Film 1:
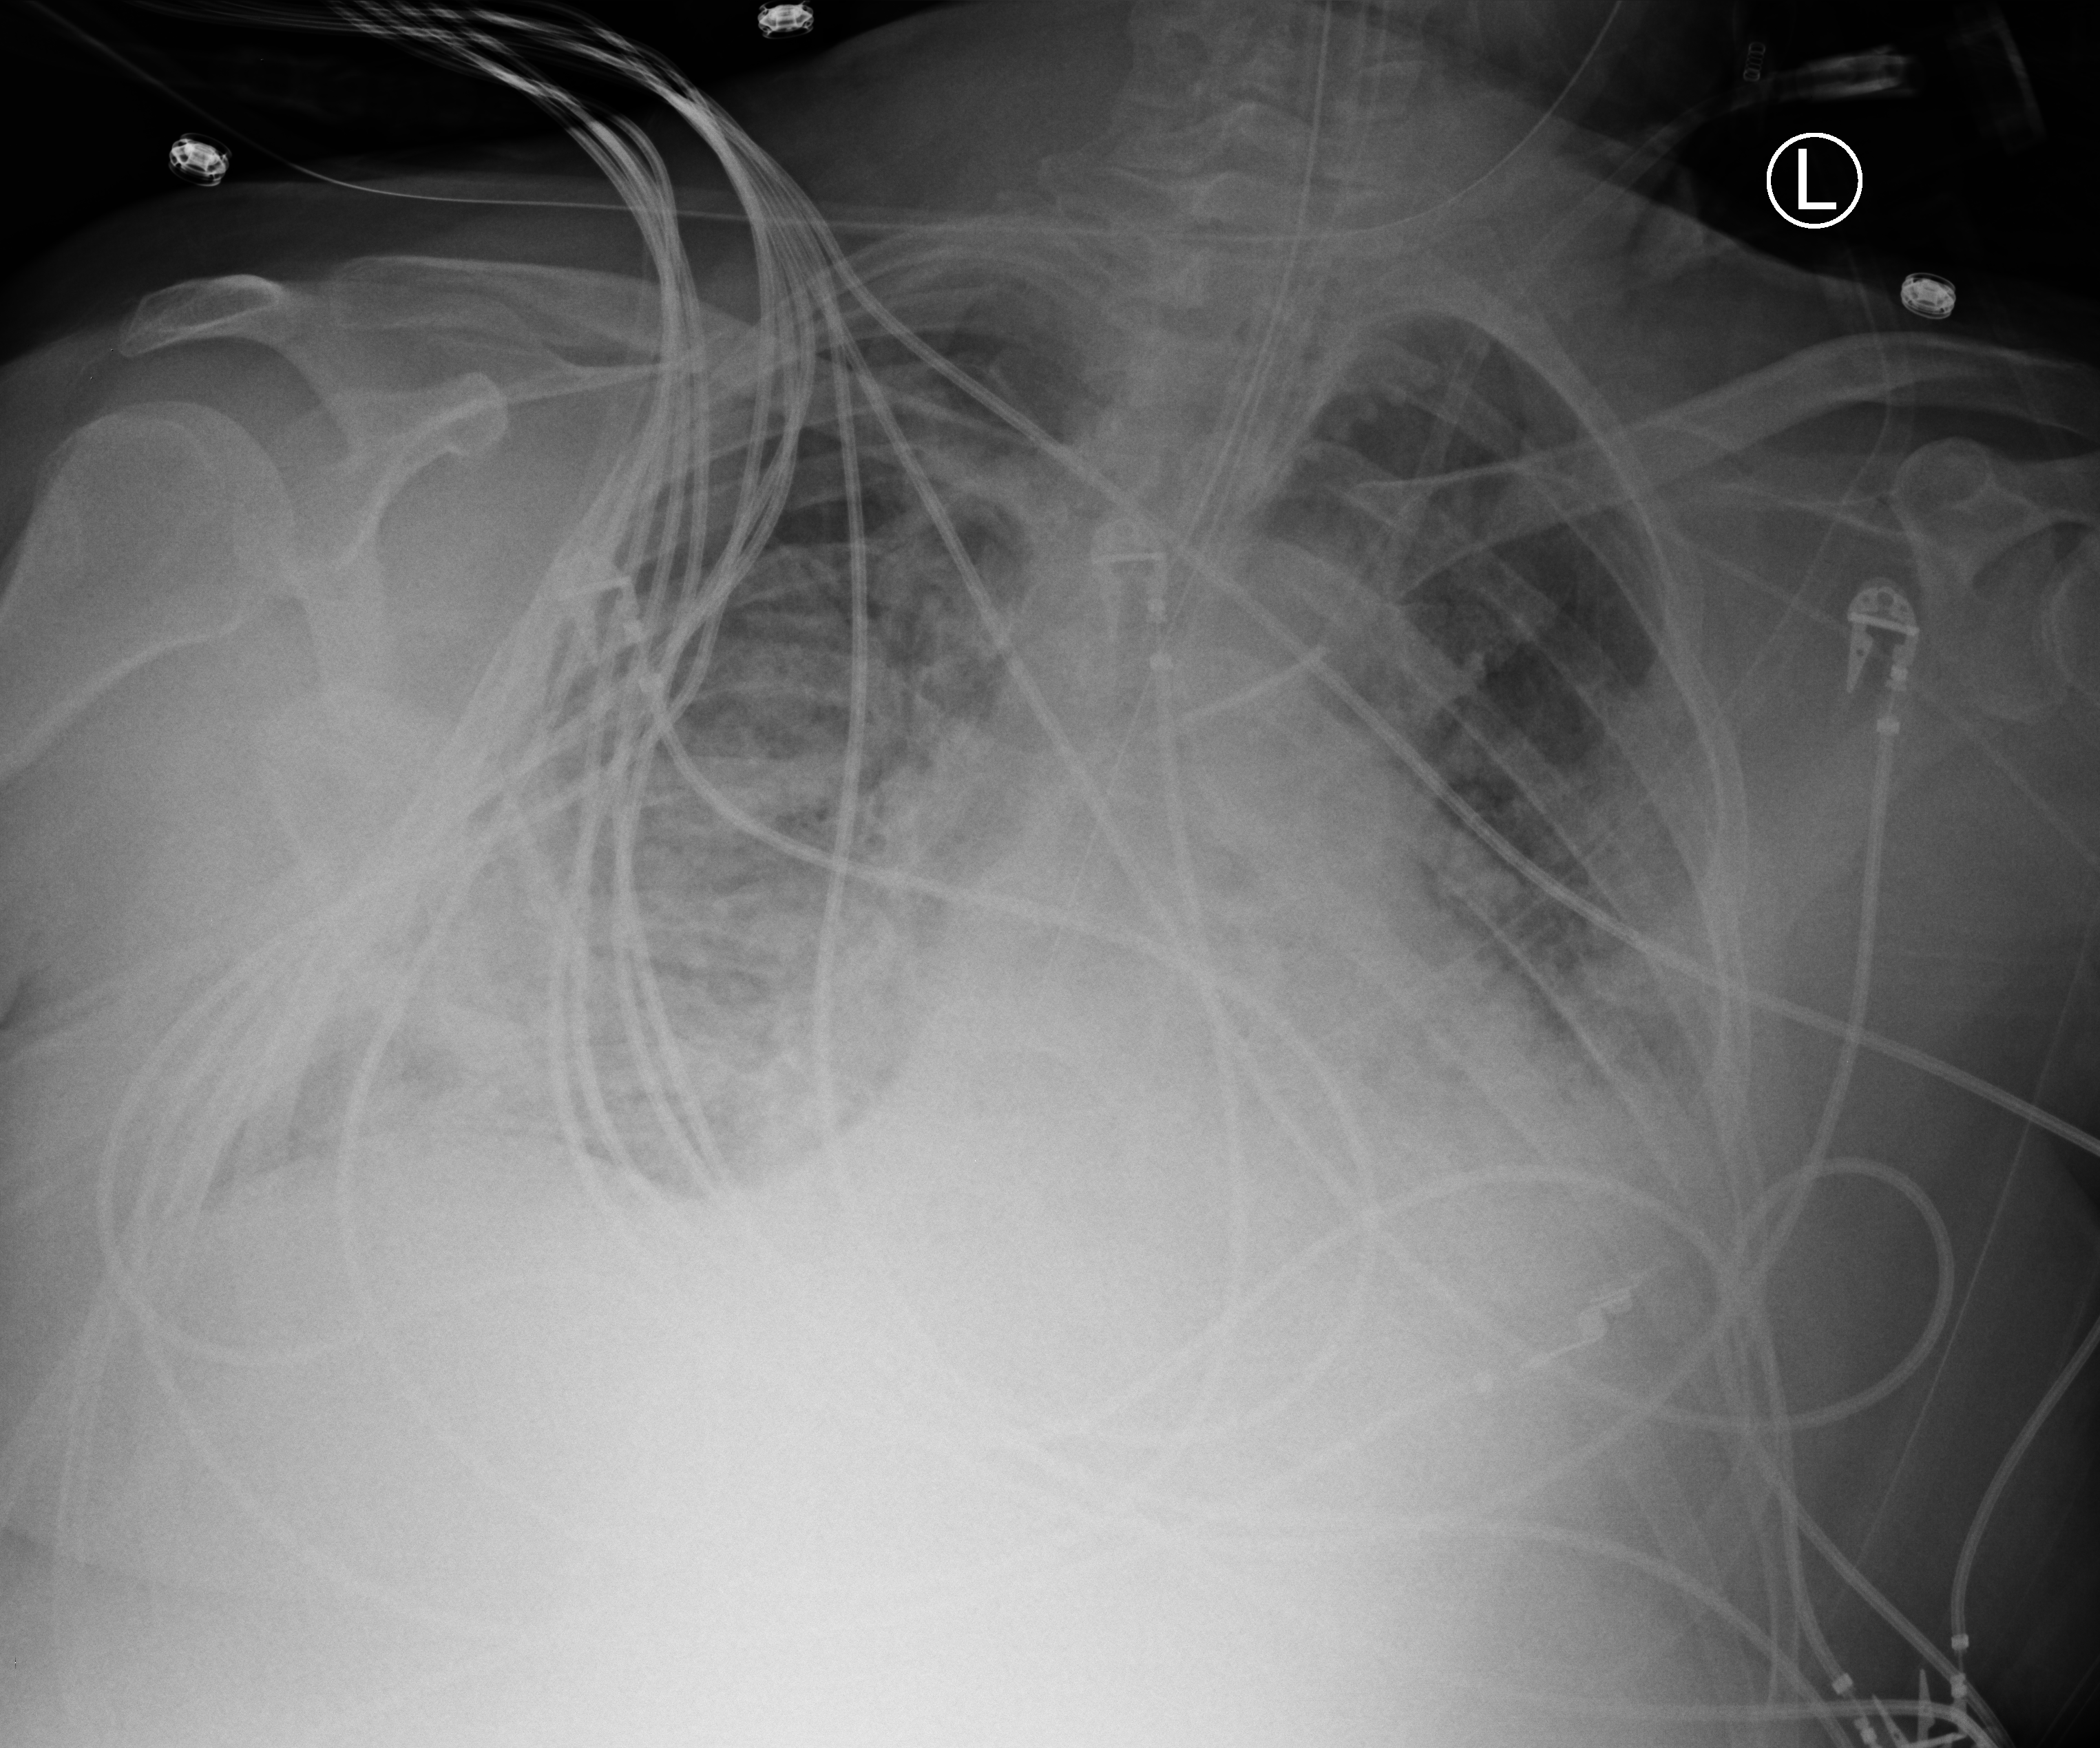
Chest X-ray, frontal view.
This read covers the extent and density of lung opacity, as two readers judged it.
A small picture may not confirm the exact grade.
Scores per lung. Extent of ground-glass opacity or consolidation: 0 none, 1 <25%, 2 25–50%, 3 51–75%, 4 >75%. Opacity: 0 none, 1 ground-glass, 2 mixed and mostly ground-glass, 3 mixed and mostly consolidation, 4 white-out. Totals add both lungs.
Reader 1: extent right 4, left 3 (total 7); opacity right 3, left 3 (total 6).
Reader 2: extent right 3, left 3 (total 6); opacity right 3, left 3 (total 6).
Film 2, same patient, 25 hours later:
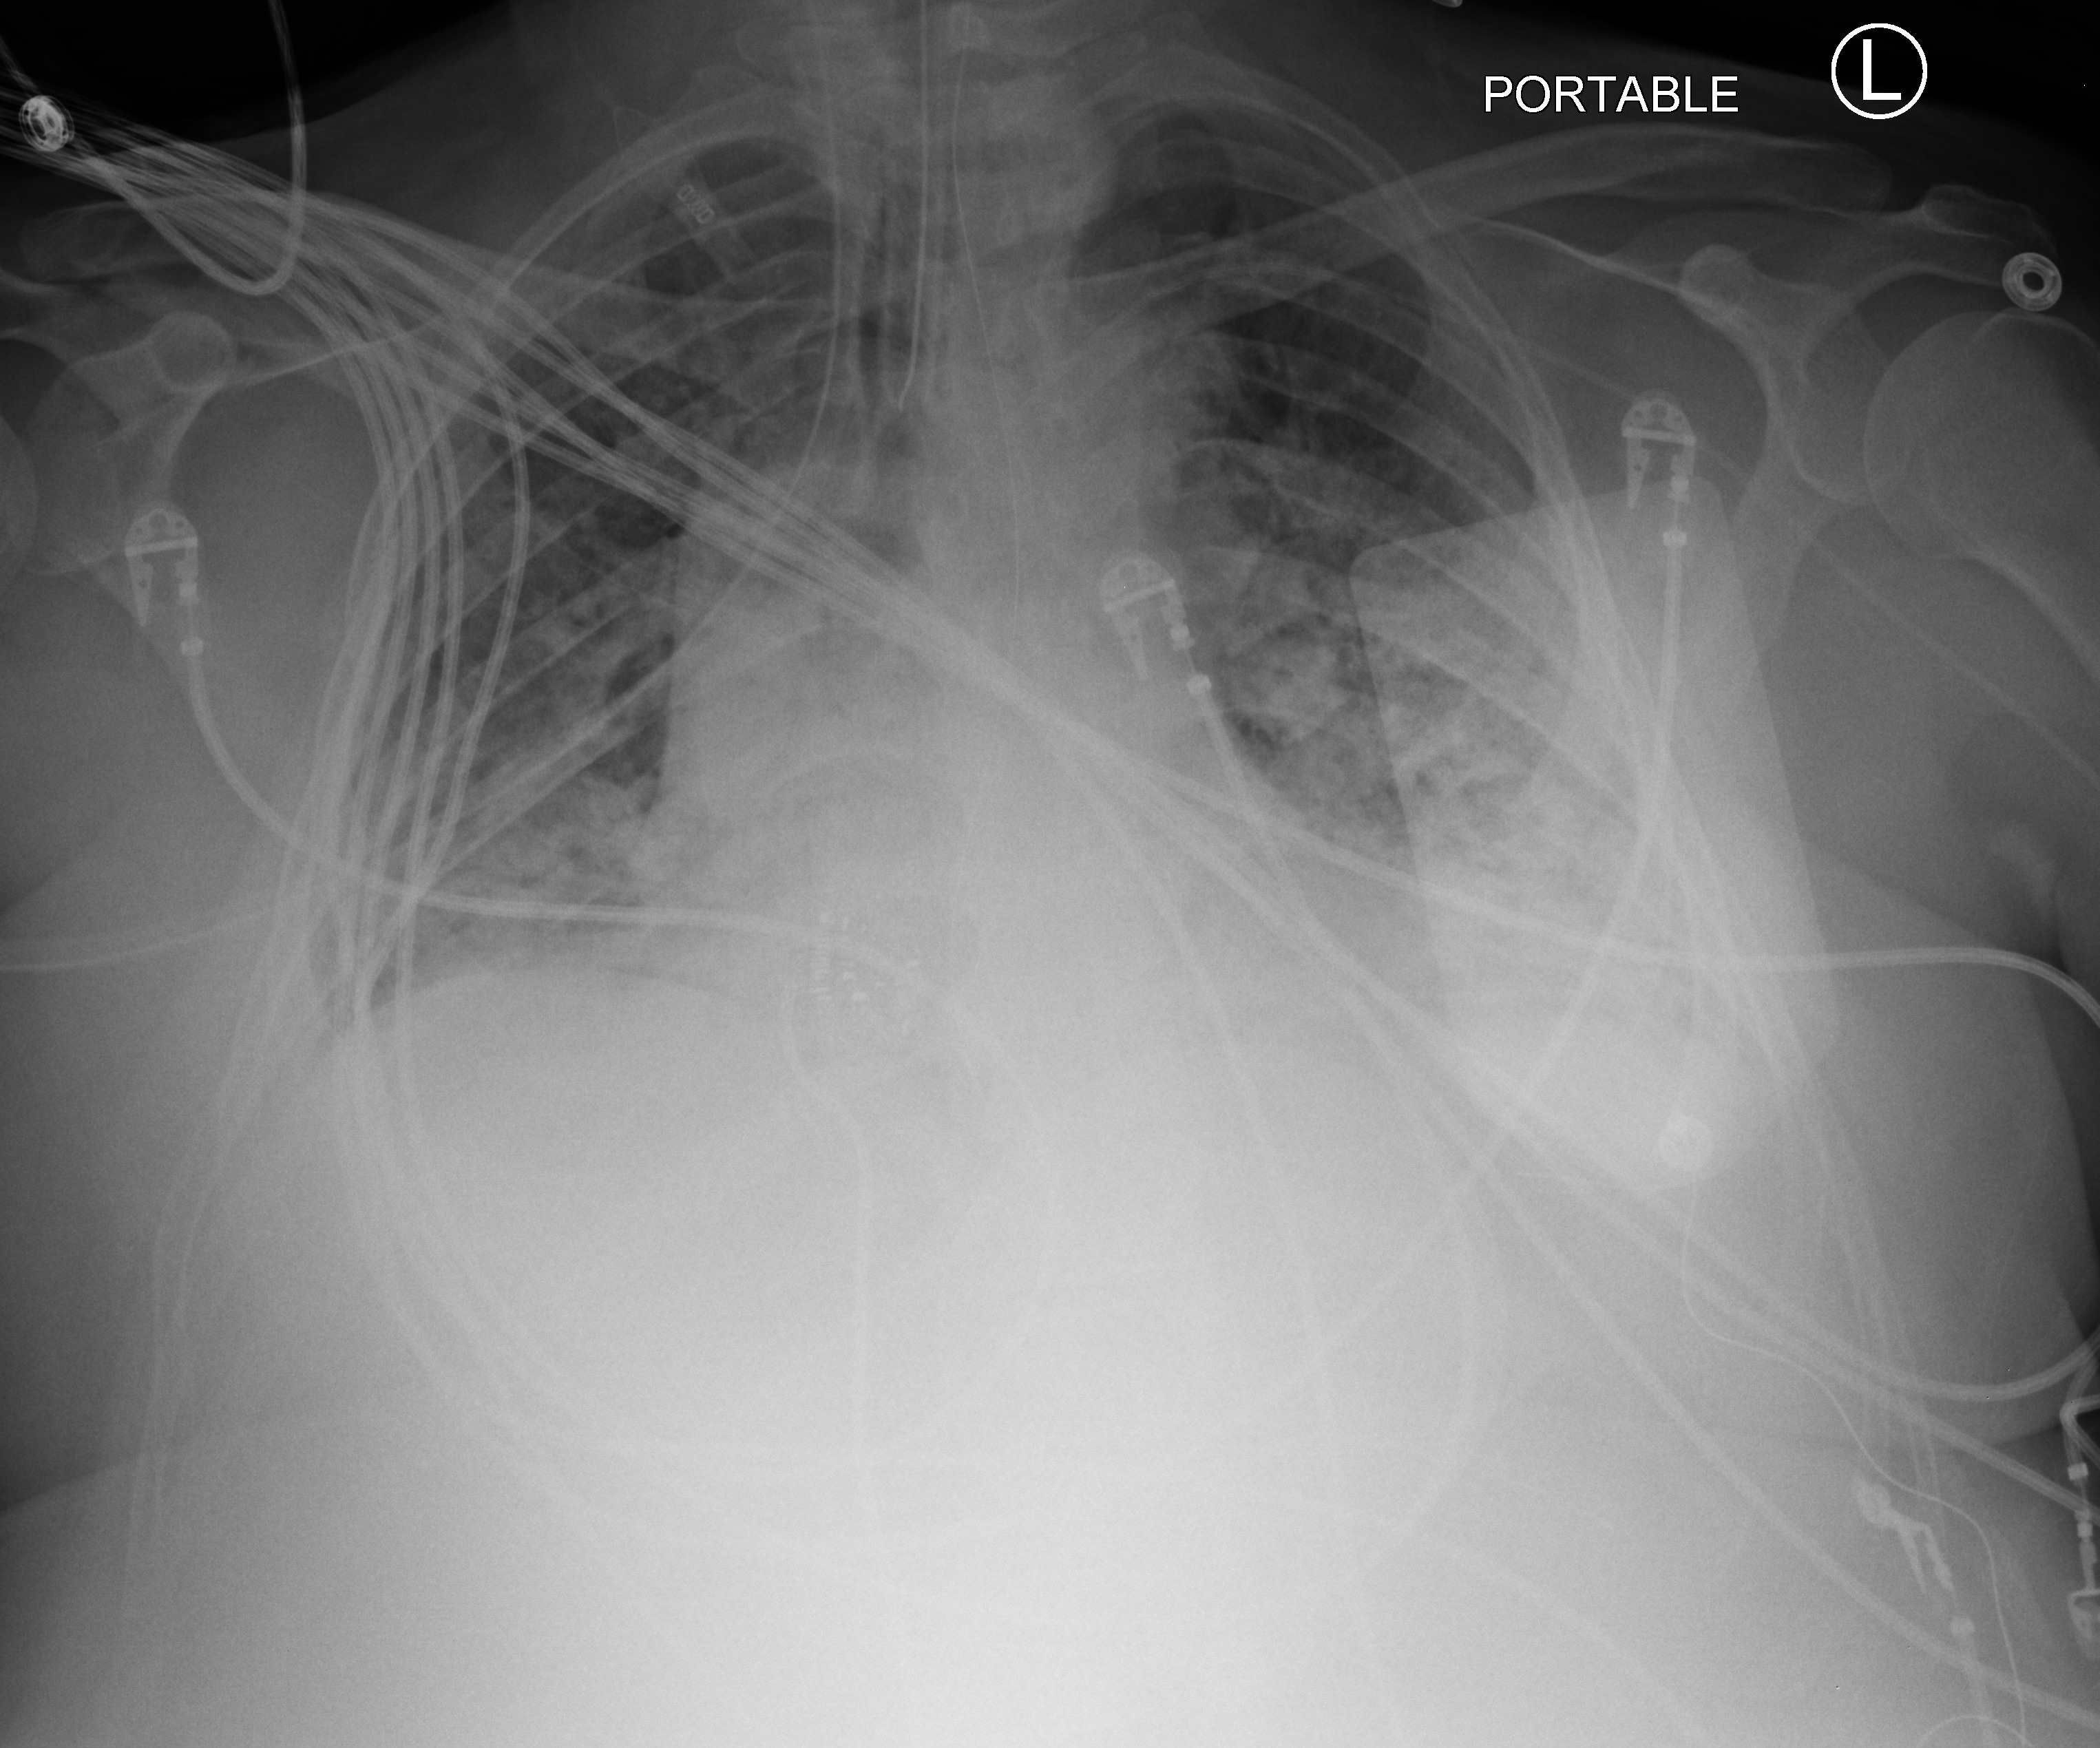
Reader 1: extent right 3, left 3 (total 6); opacity right 1, left 1 (total 2).
Reader 2: extent right 3, left 3 (total 6); opacity right 2, left 2 (total 4).
Note: rotated film.
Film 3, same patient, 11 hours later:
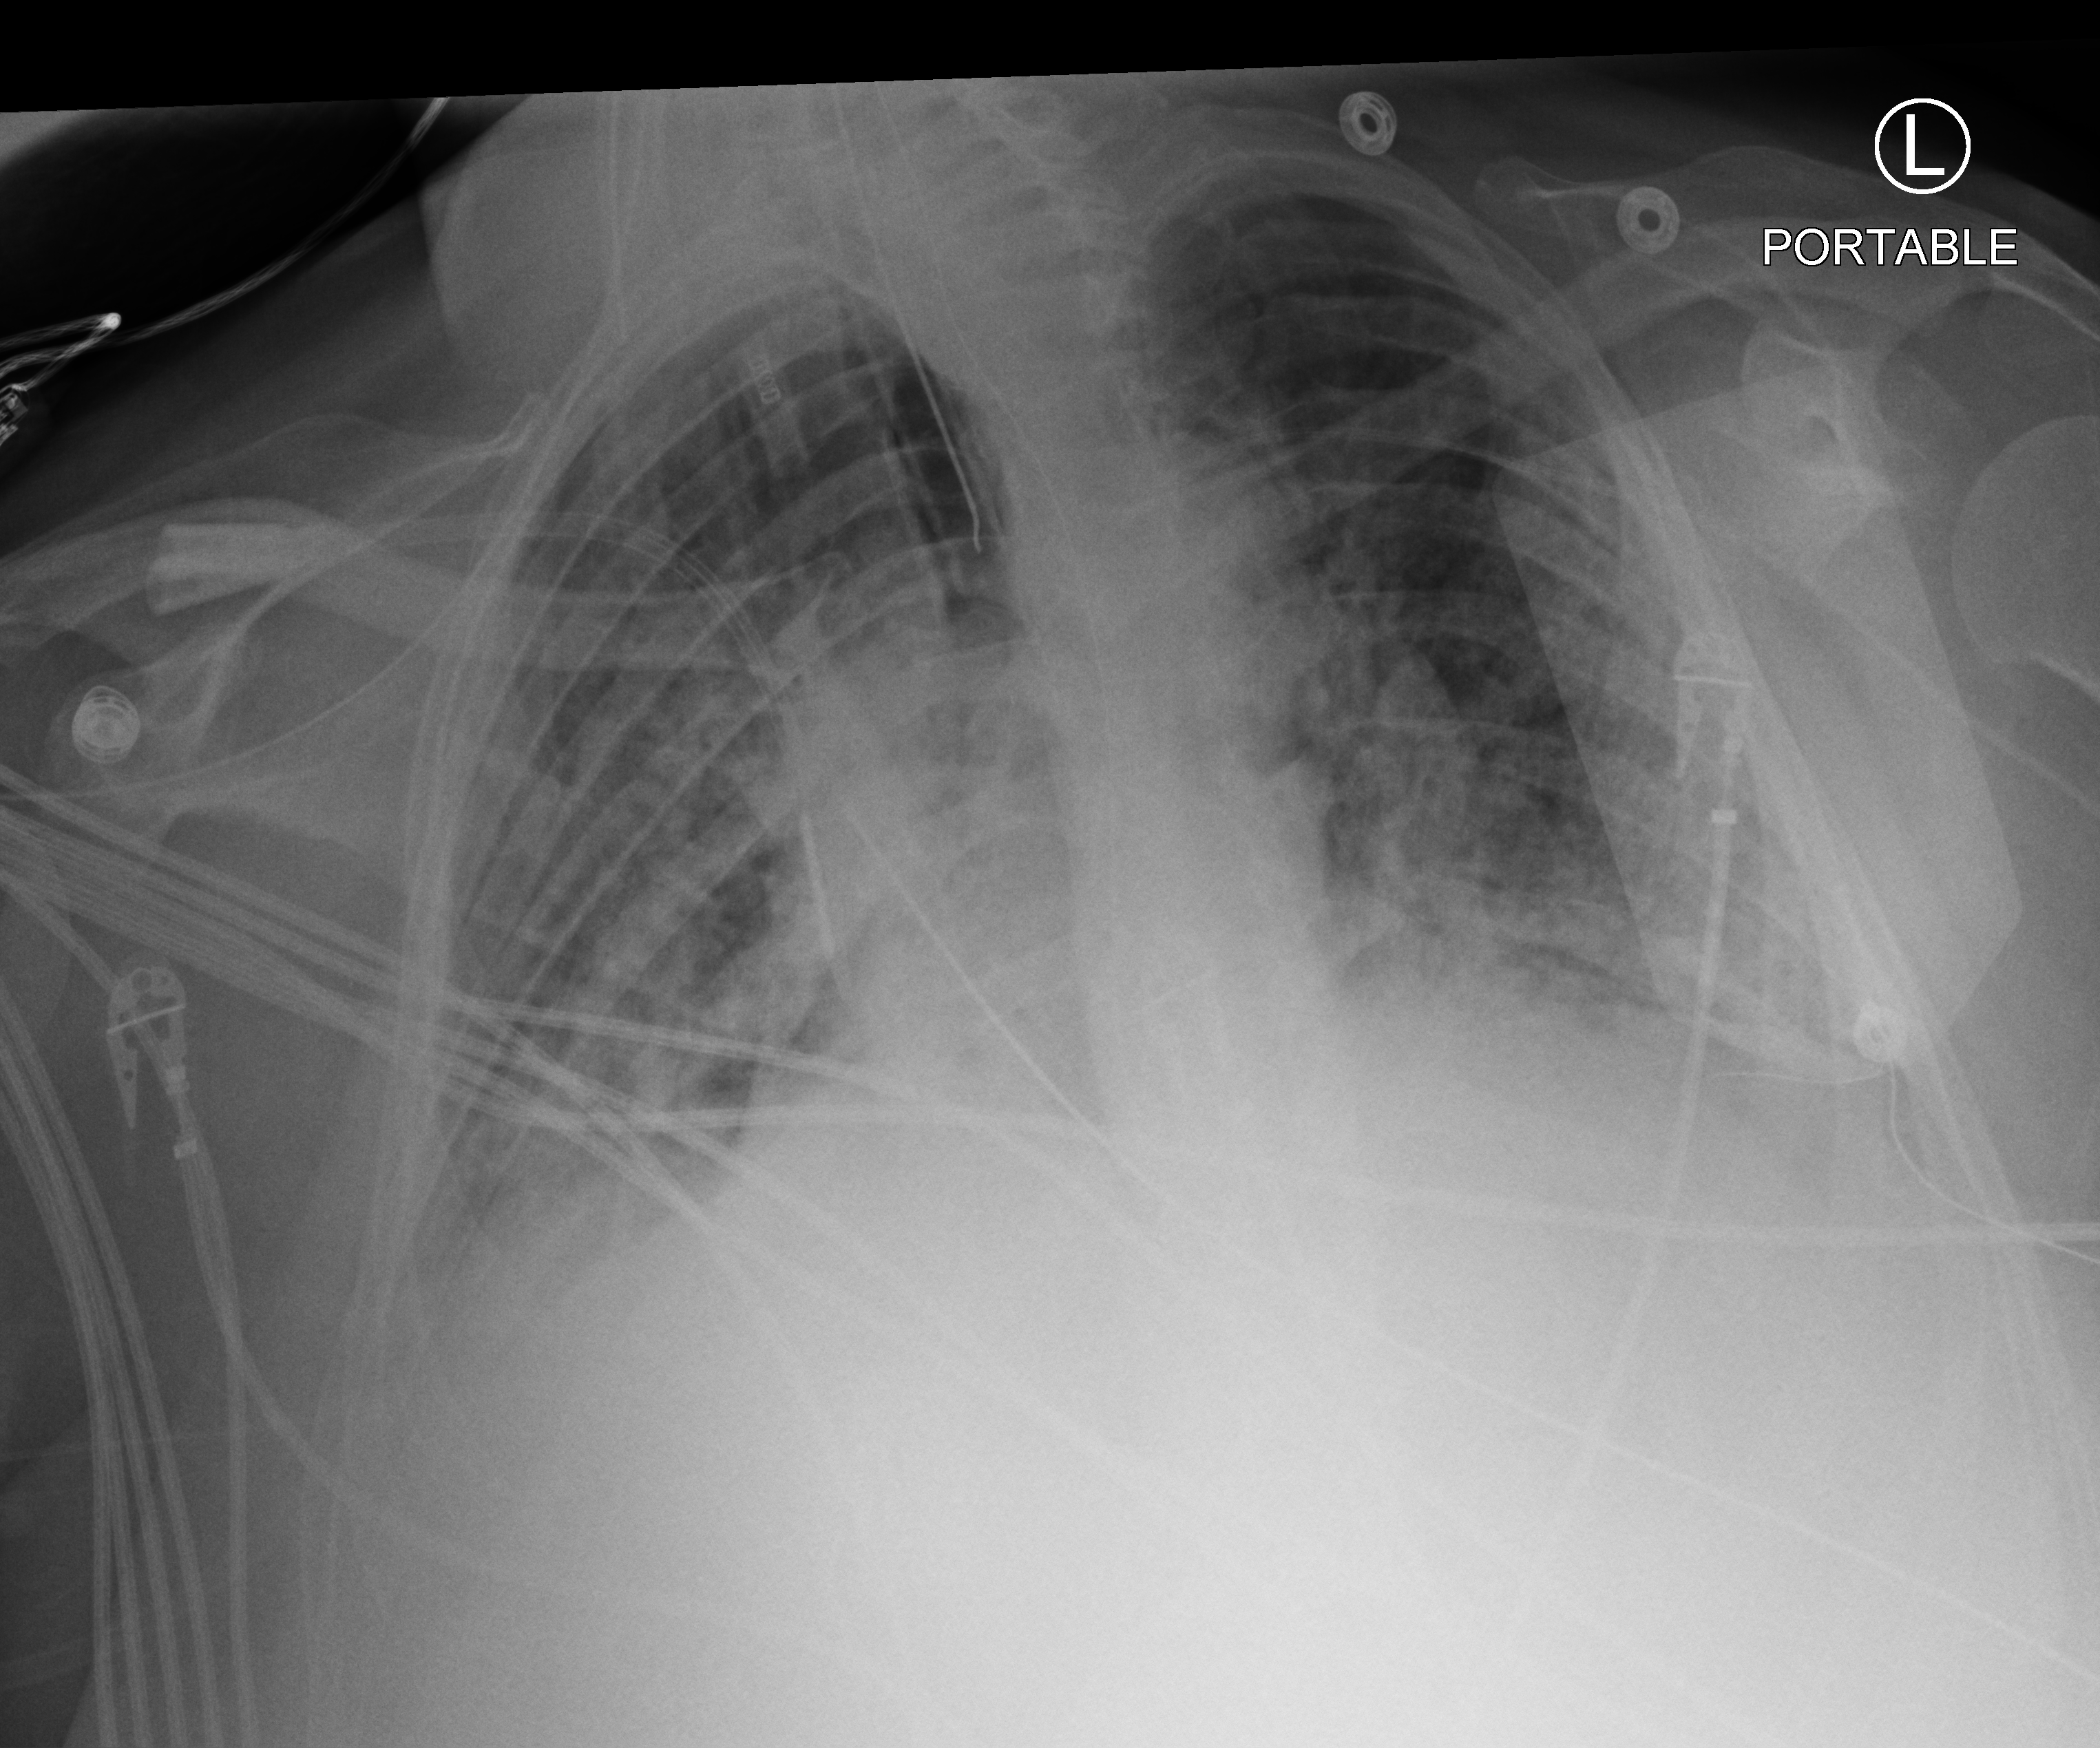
Reader 1: extent right 3, left 3 (total 6); opacity right 1, left 1 (total 2).
Reader 2: extent right 3, left 2 (total 5); opacity right 2, left 2 (total 4).
From the first film to the last, mean total extent fell from 6.5 to 5.5 of 8.